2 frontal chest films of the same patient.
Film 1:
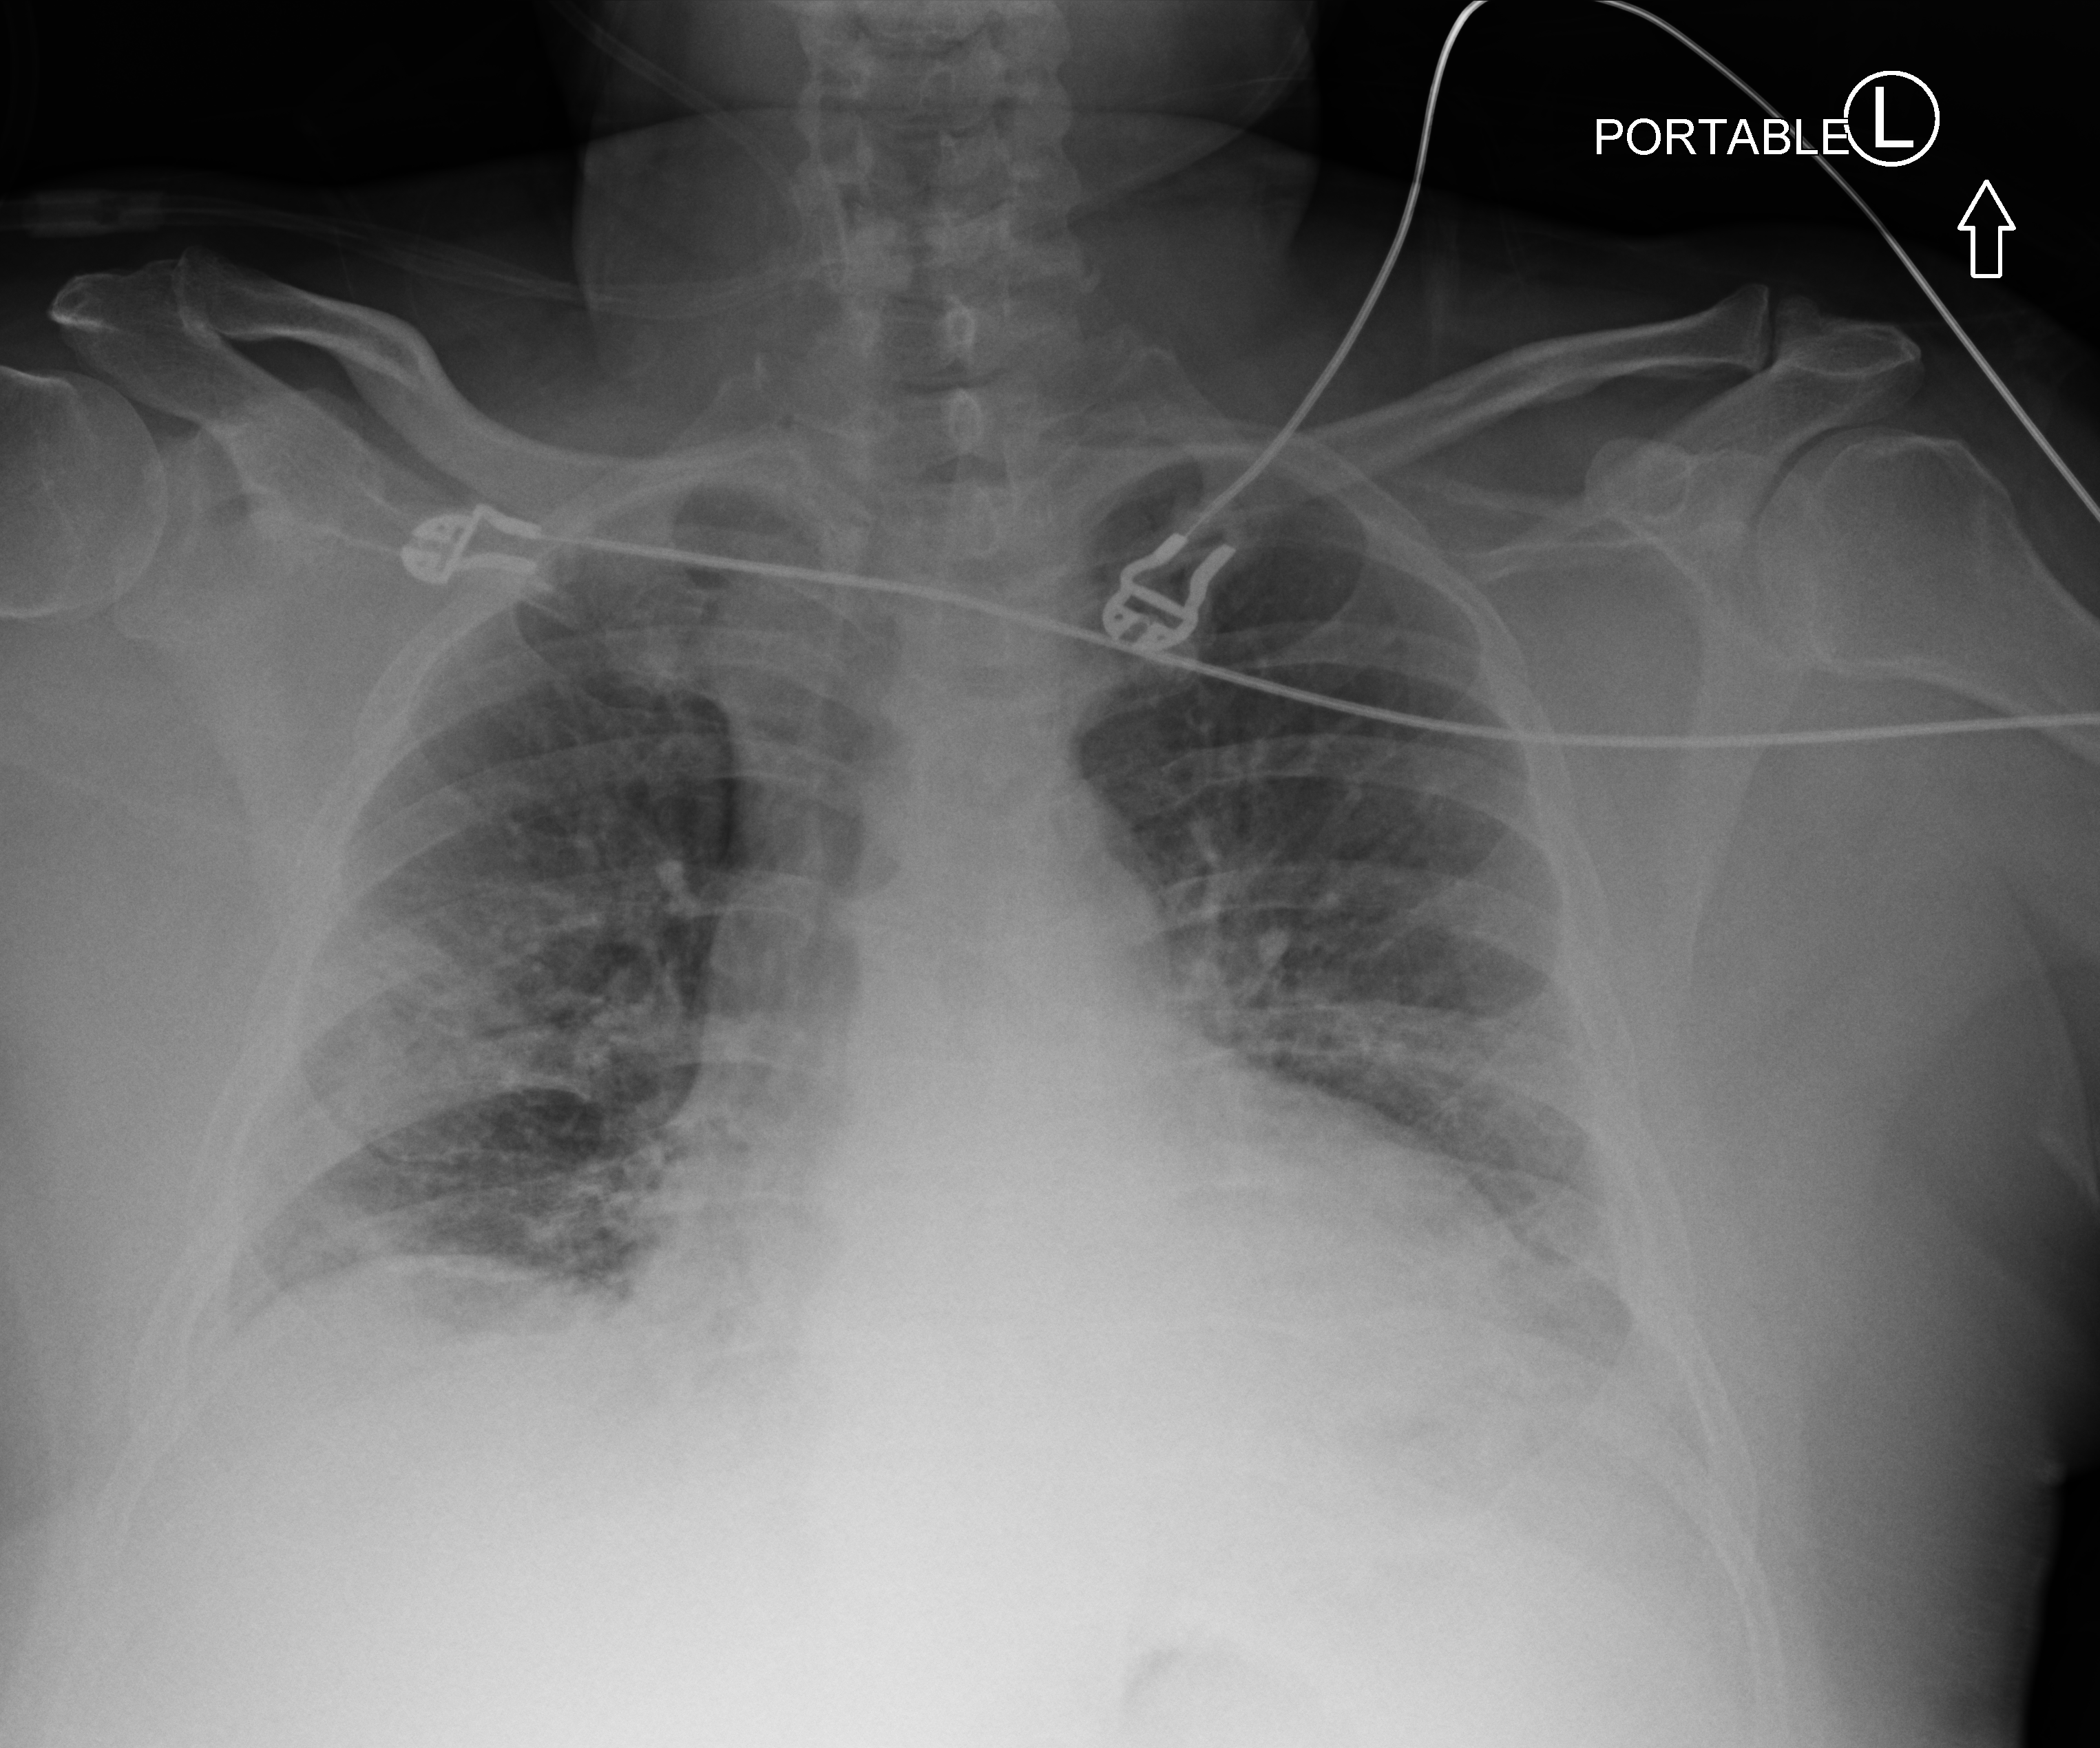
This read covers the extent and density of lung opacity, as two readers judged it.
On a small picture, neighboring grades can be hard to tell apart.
Right lung: one reader saw mixed opacity, mostly ground-glass, involving 25–50%; the other saw ground-glass opacity, involving 25–50%. Left lung: ground-glass opacity, involving under 25%.
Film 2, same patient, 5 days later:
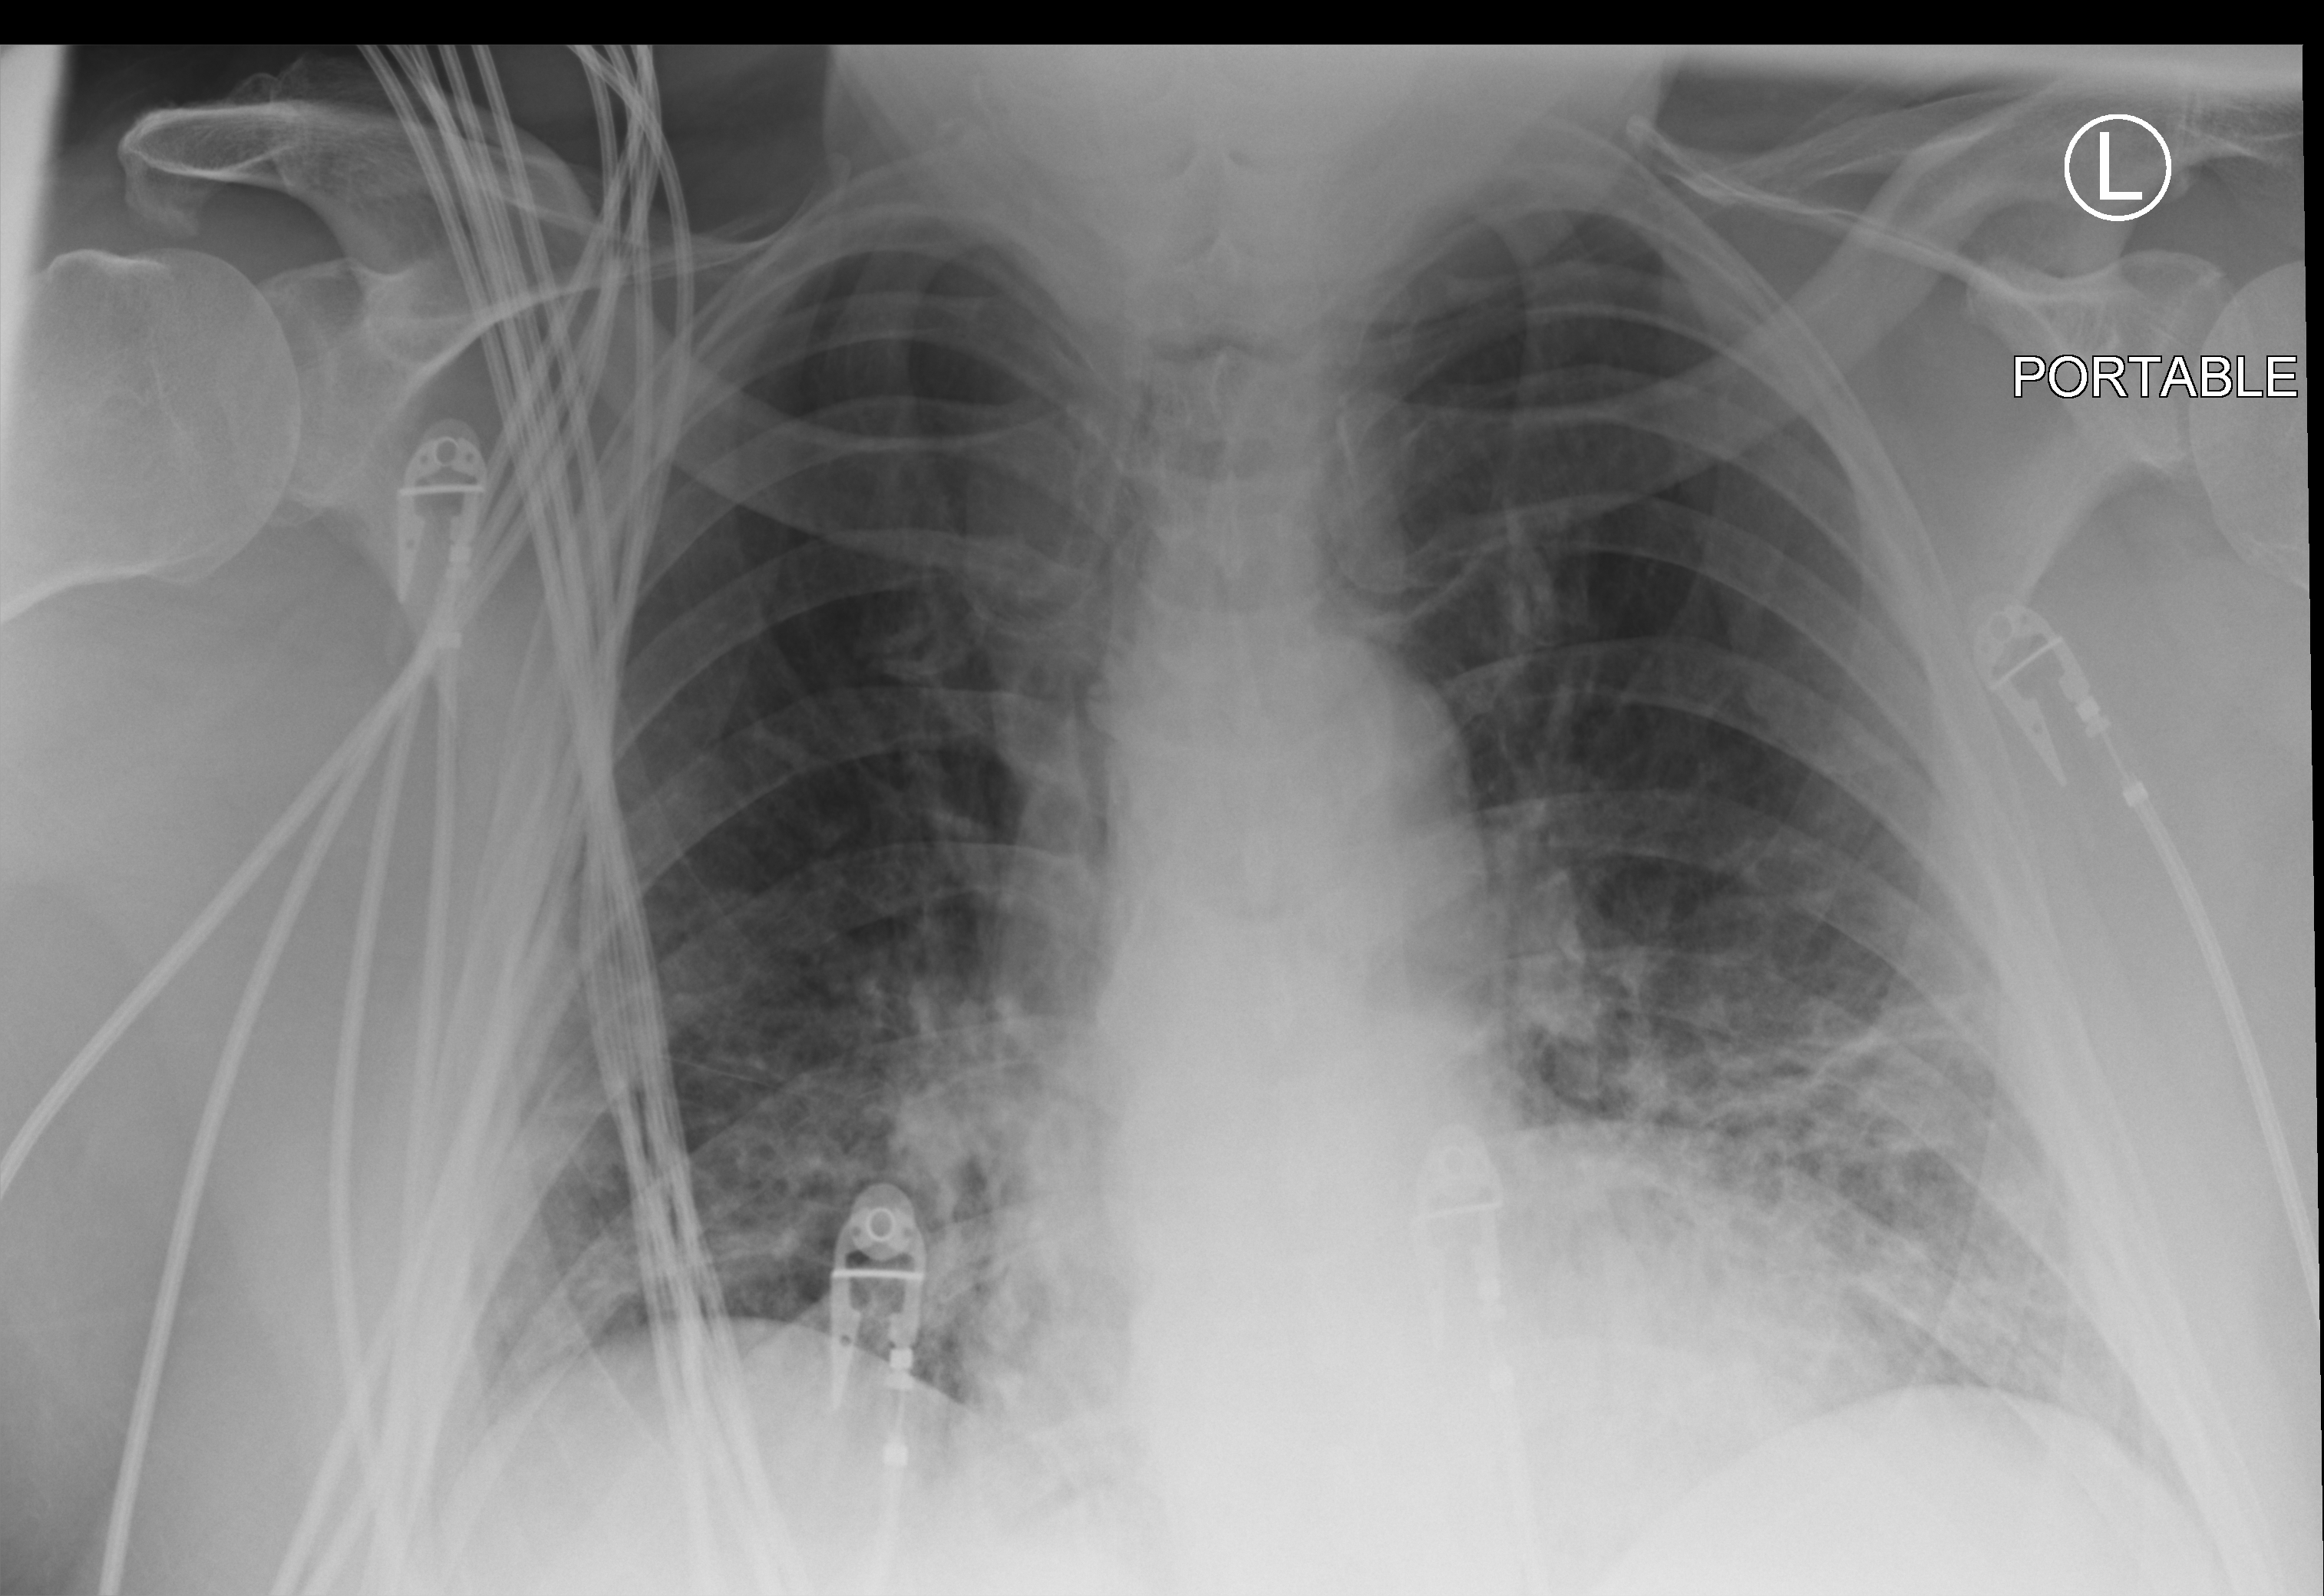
Right lung: one reader saw ground-glass opacity, involving 25–50%; the other saw mixed opacity, mostly ground-glass, involving under 25%. Left lung: one reader saw ground-glass opacity, involving 25–50%; the other saw mixed opacity, mostly ground-glass, involving 25–50%.
Mean total extent rose from 3 of 8 on the first film to 3.5 on the last.